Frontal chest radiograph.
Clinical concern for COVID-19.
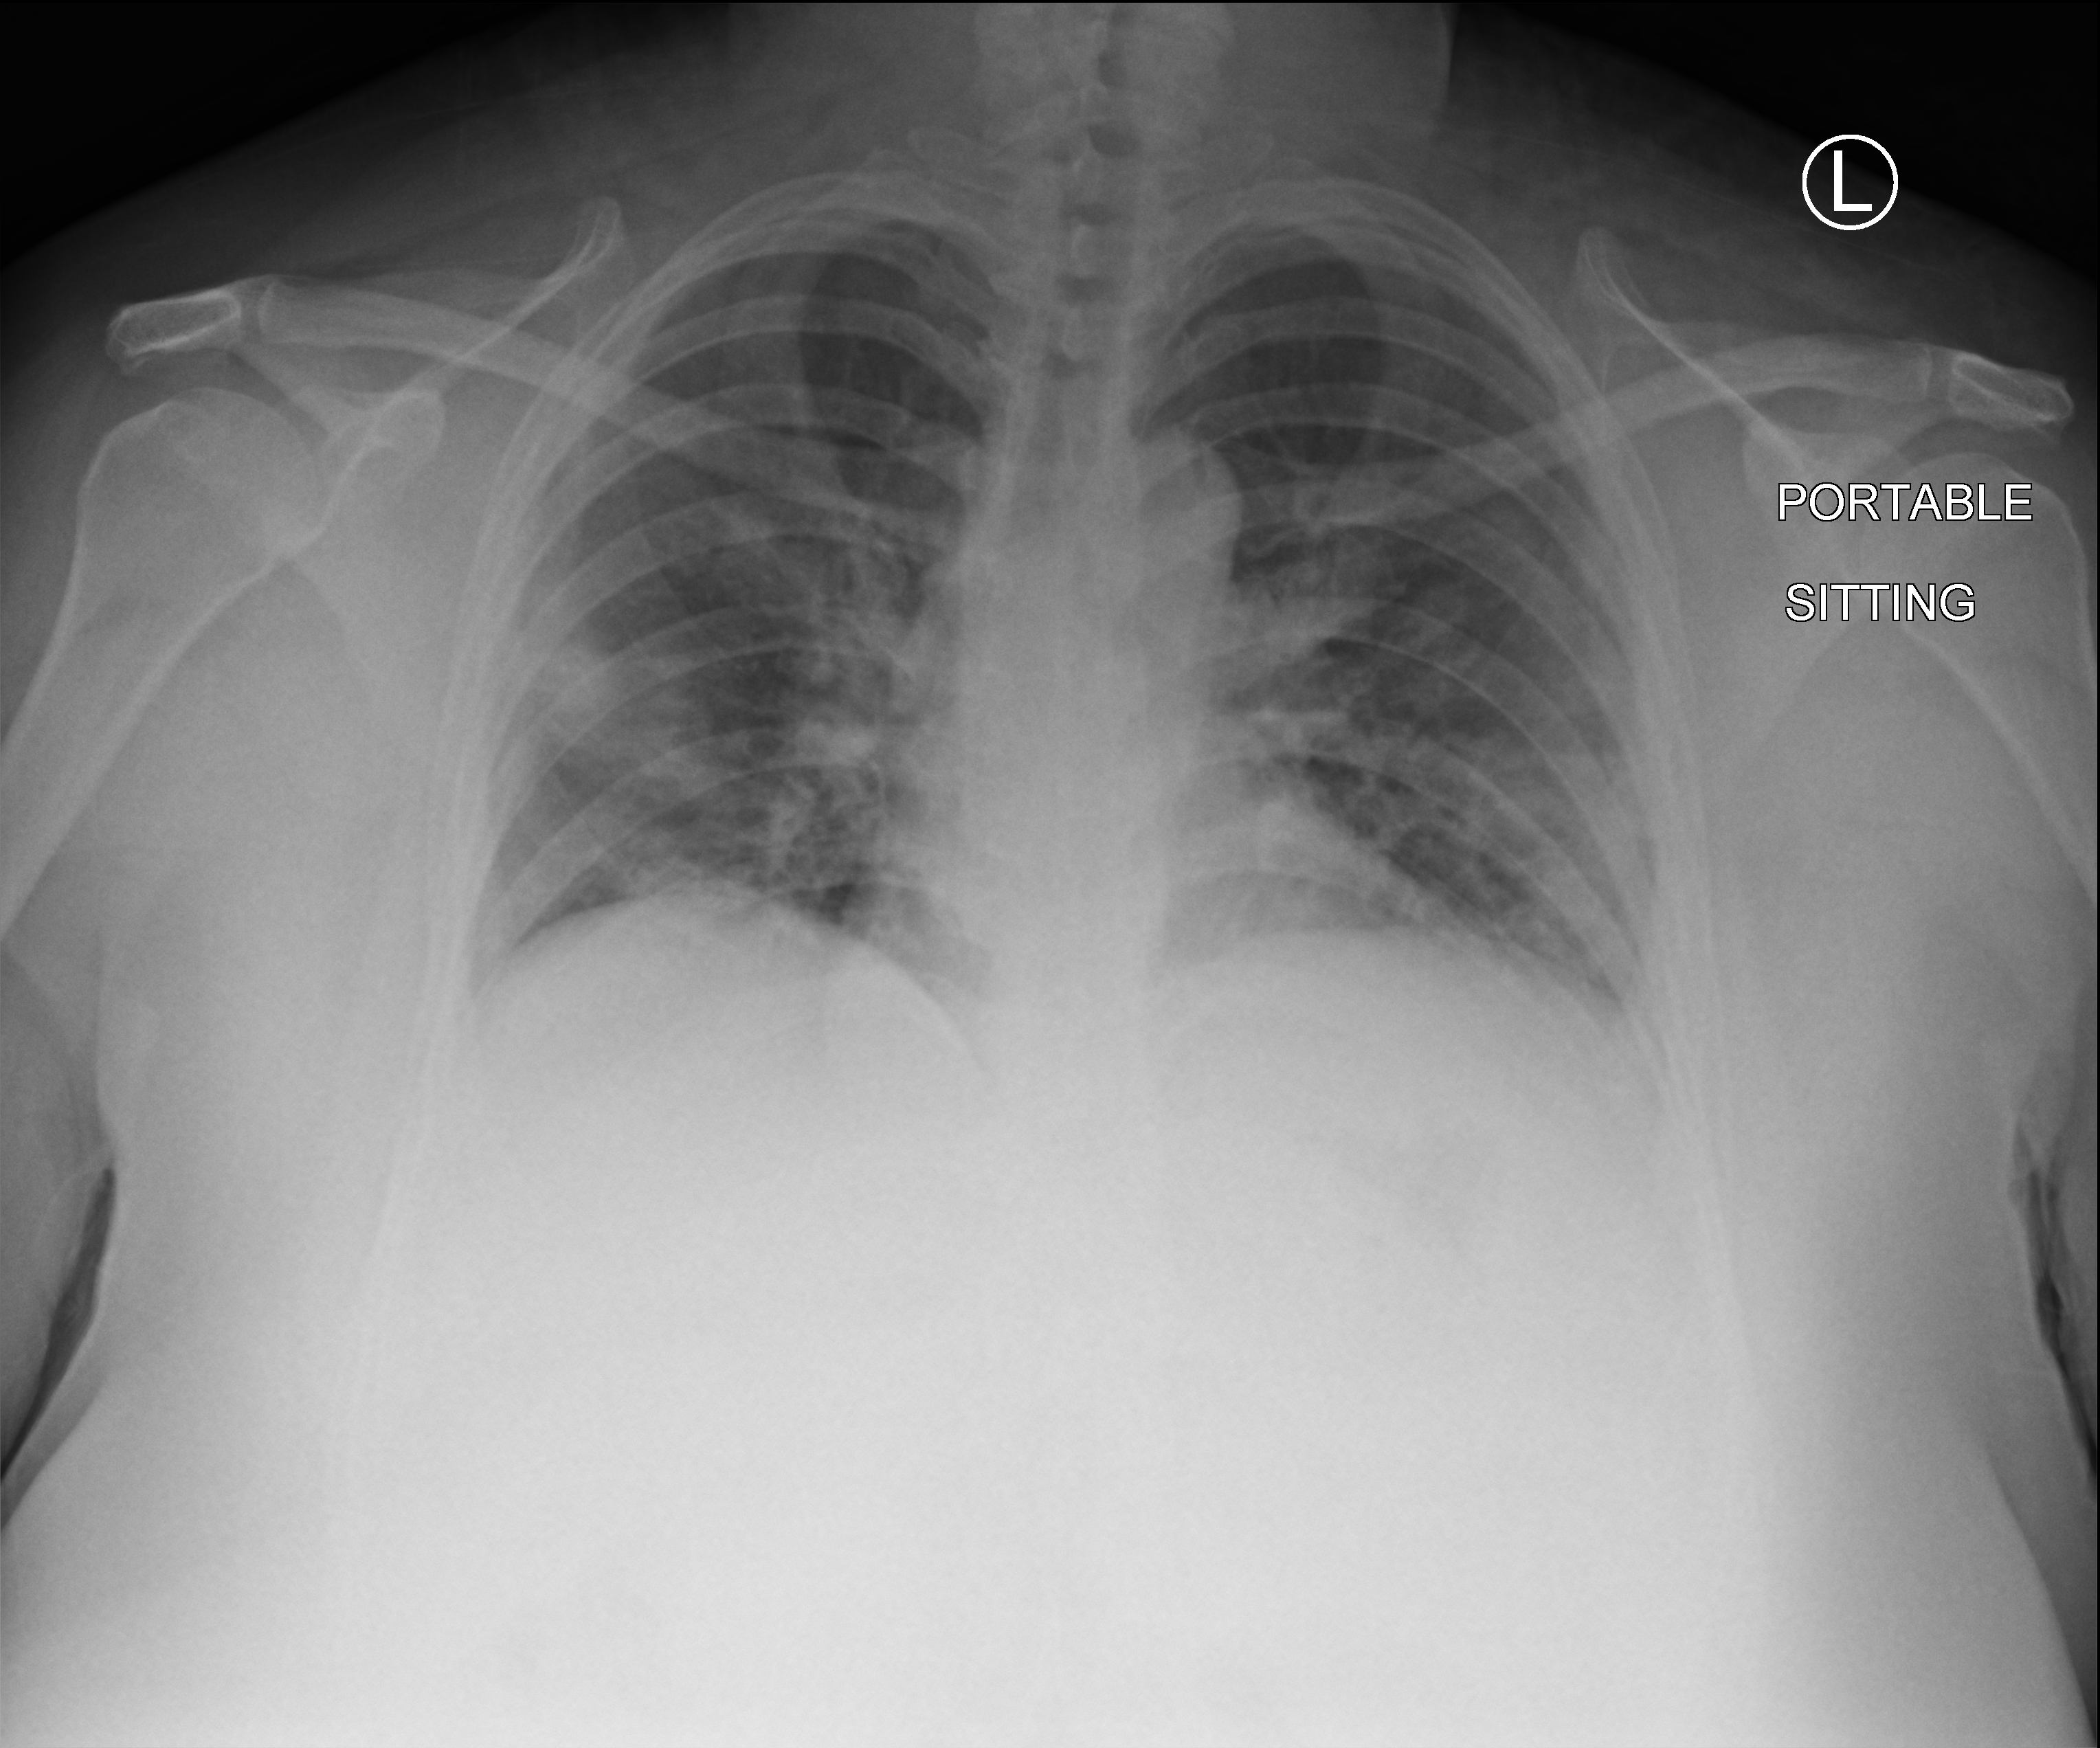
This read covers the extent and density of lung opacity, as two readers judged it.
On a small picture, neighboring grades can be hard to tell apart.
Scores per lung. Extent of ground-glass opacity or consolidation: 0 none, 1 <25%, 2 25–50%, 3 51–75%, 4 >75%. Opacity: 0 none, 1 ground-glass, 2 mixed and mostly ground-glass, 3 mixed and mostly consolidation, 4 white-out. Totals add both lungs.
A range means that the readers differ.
Right lung extent 2, opacity 2; left lung extent 2, opacity 1–2. Mean totals: extent 4 of 8, opacity 3.5 of 8.